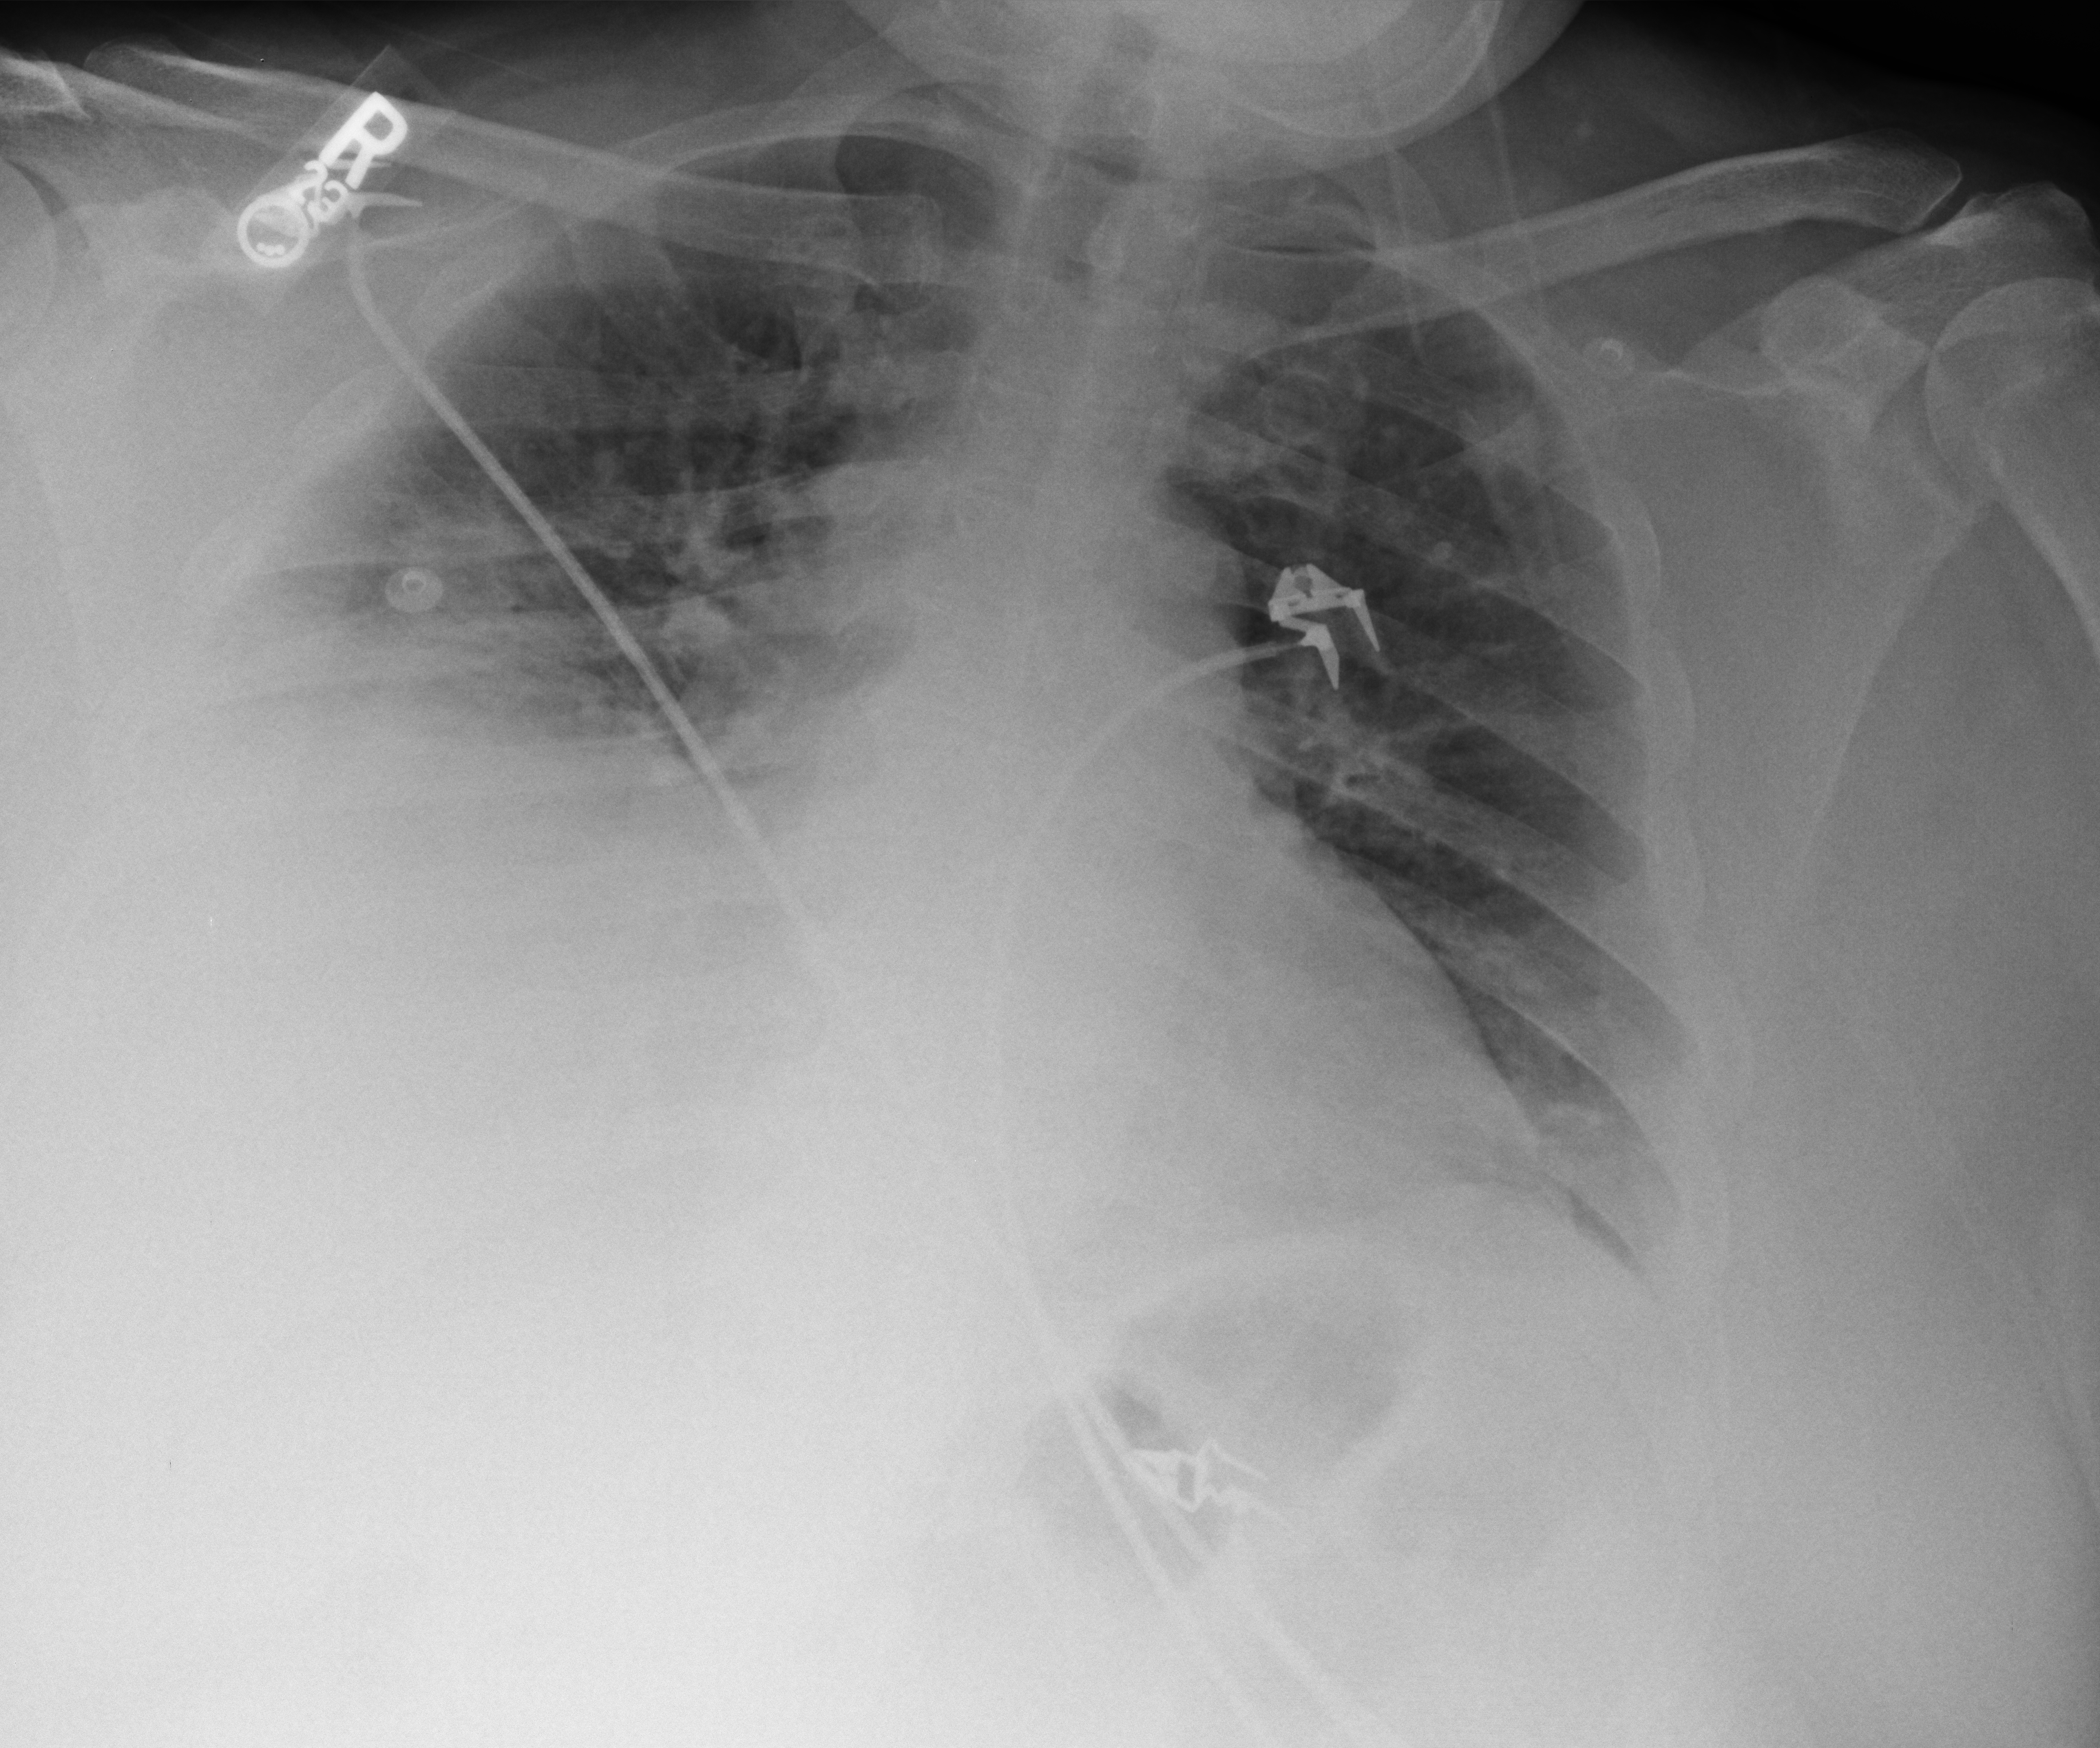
Frontal chest film.
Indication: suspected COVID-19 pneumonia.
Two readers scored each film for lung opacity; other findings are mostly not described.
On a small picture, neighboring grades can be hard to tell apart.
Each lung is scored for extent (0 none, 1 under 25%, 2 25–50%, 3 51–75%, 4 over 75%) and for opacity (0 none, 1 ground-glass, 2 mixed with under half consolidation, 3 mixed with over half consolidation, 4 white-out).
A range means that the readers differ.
Right lung extent 1–2, opacity 2–3; left lung extent 1–2, opacity 2. Mean totals: extent 3 of 8, opacity 4.5 of 8.